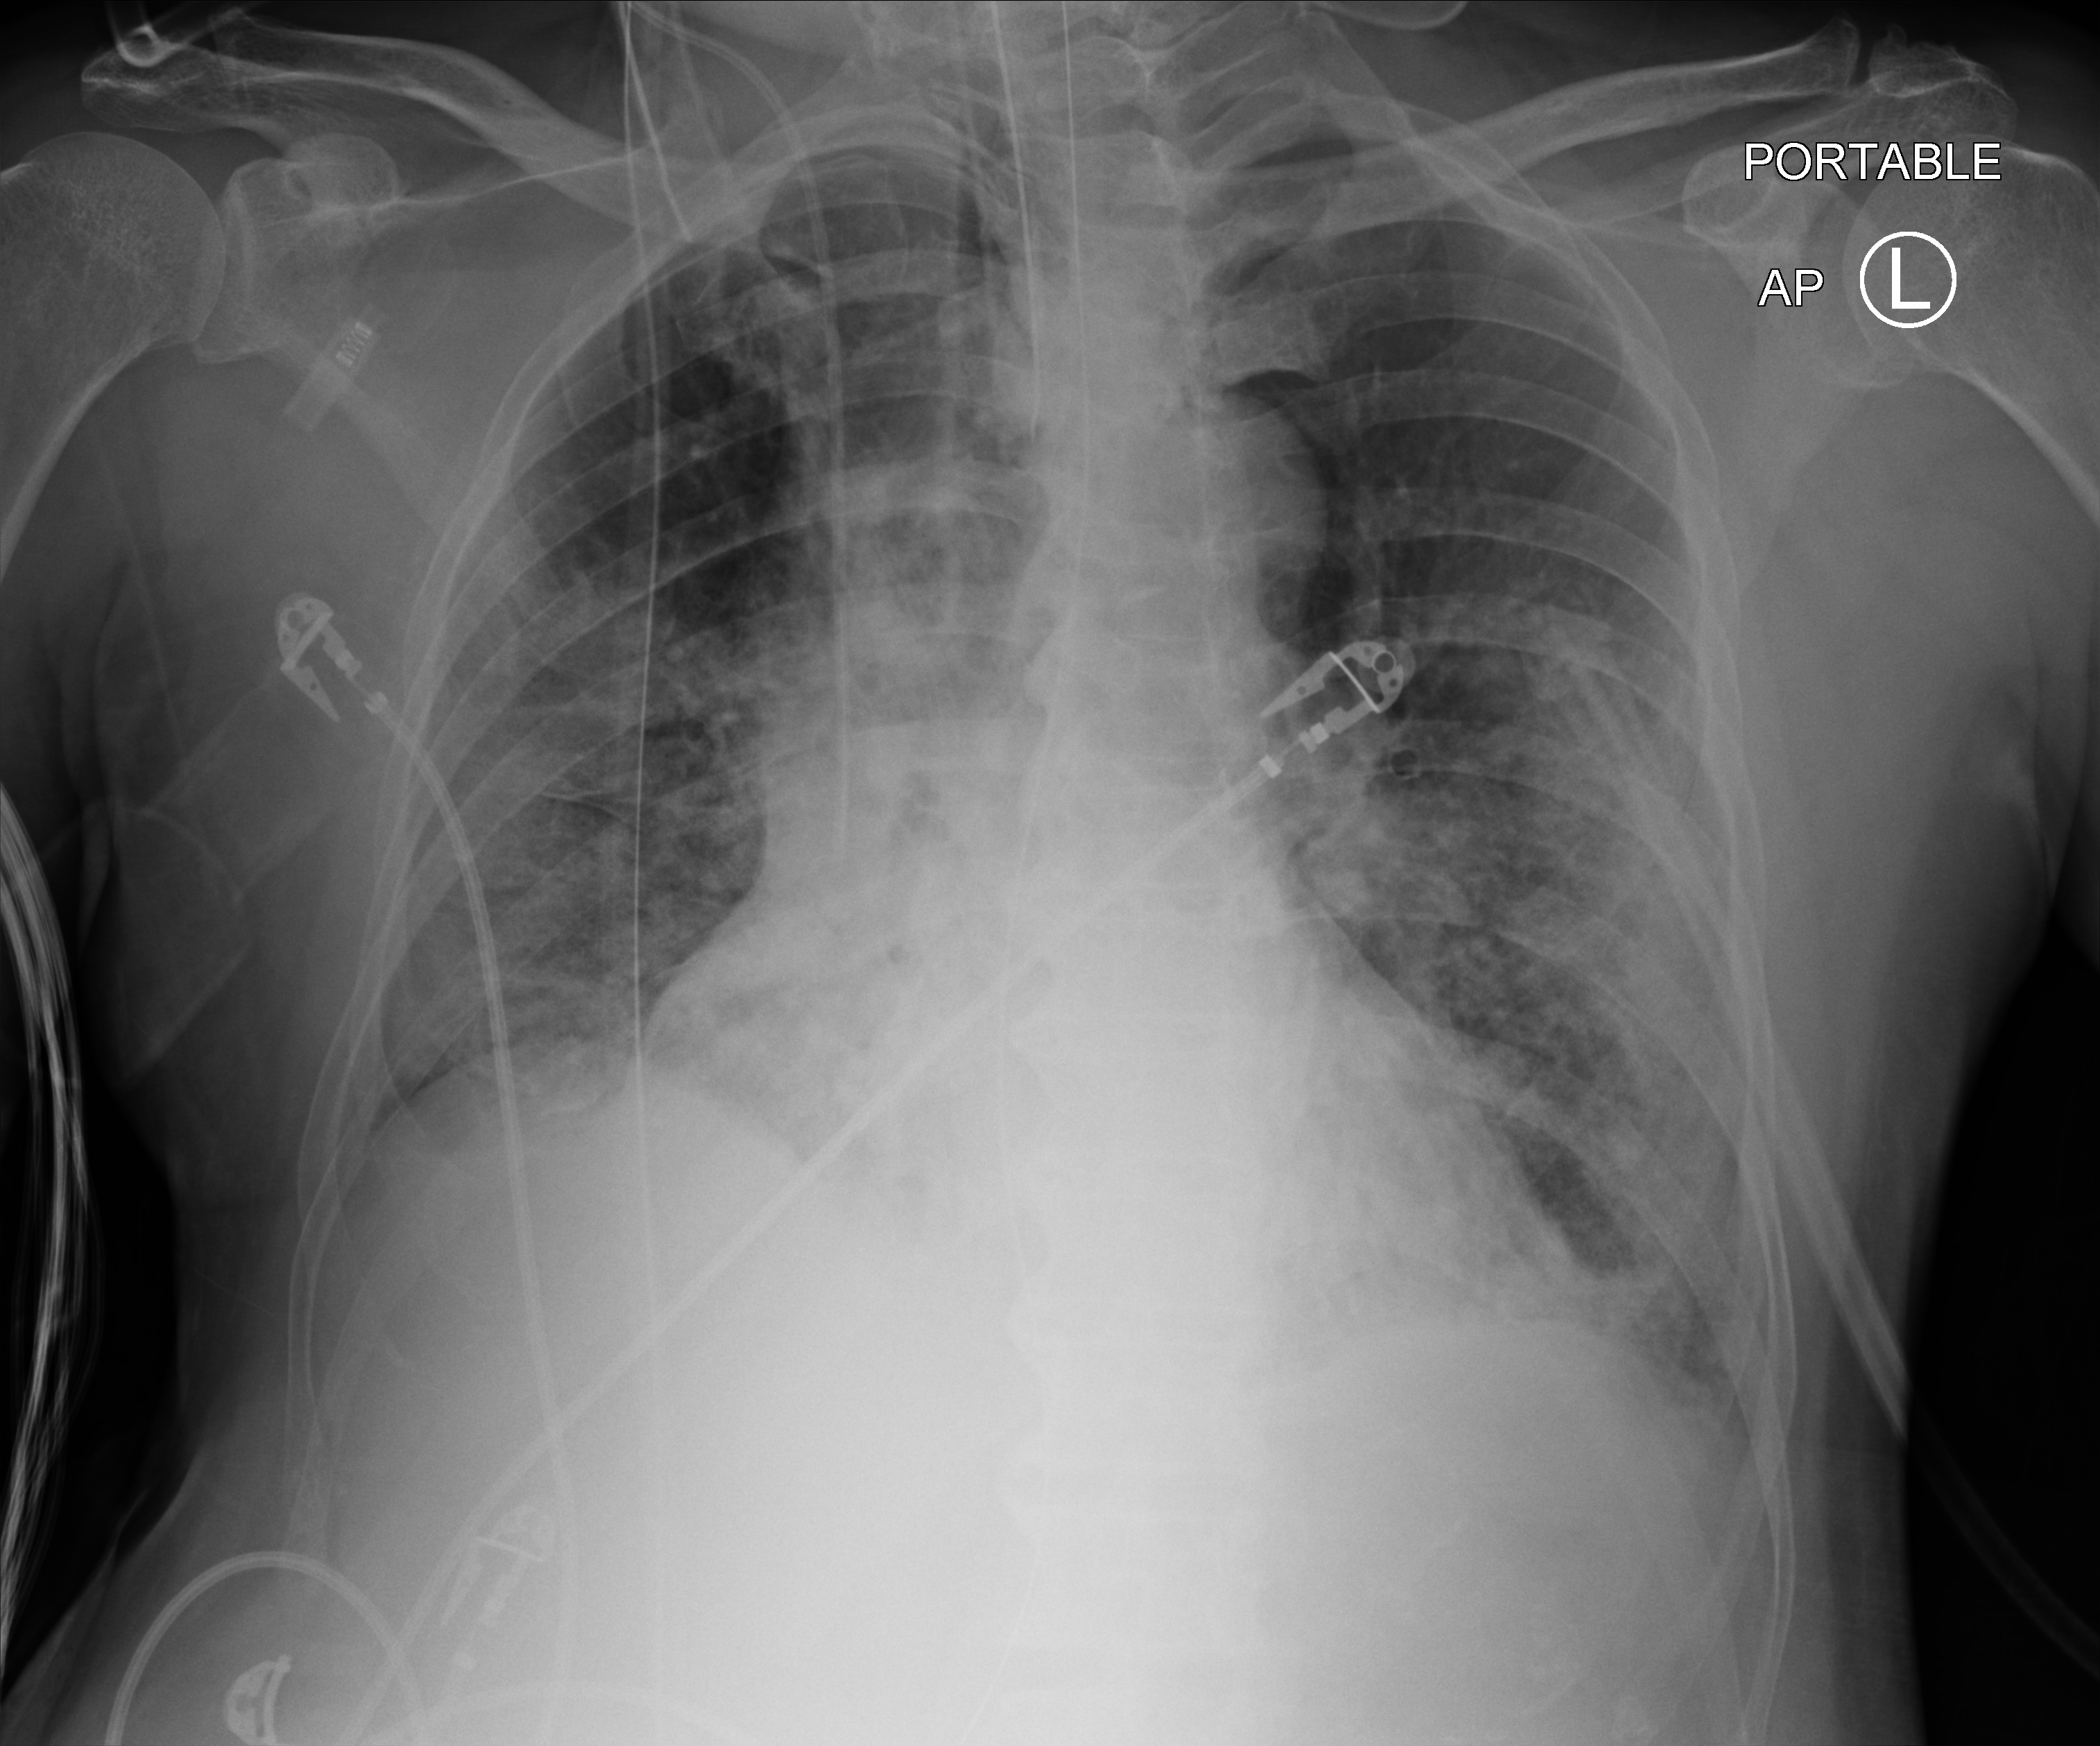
Frontal chest film.
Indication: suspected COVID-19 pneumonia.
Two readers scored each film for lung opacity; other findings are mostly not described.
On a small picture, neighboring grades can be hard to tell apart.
Right lung: mixed opacity, mostly ground-glass, involving 51–75%. Left lung: mixed opacity, mostly ground-glass, involving 51–75%.